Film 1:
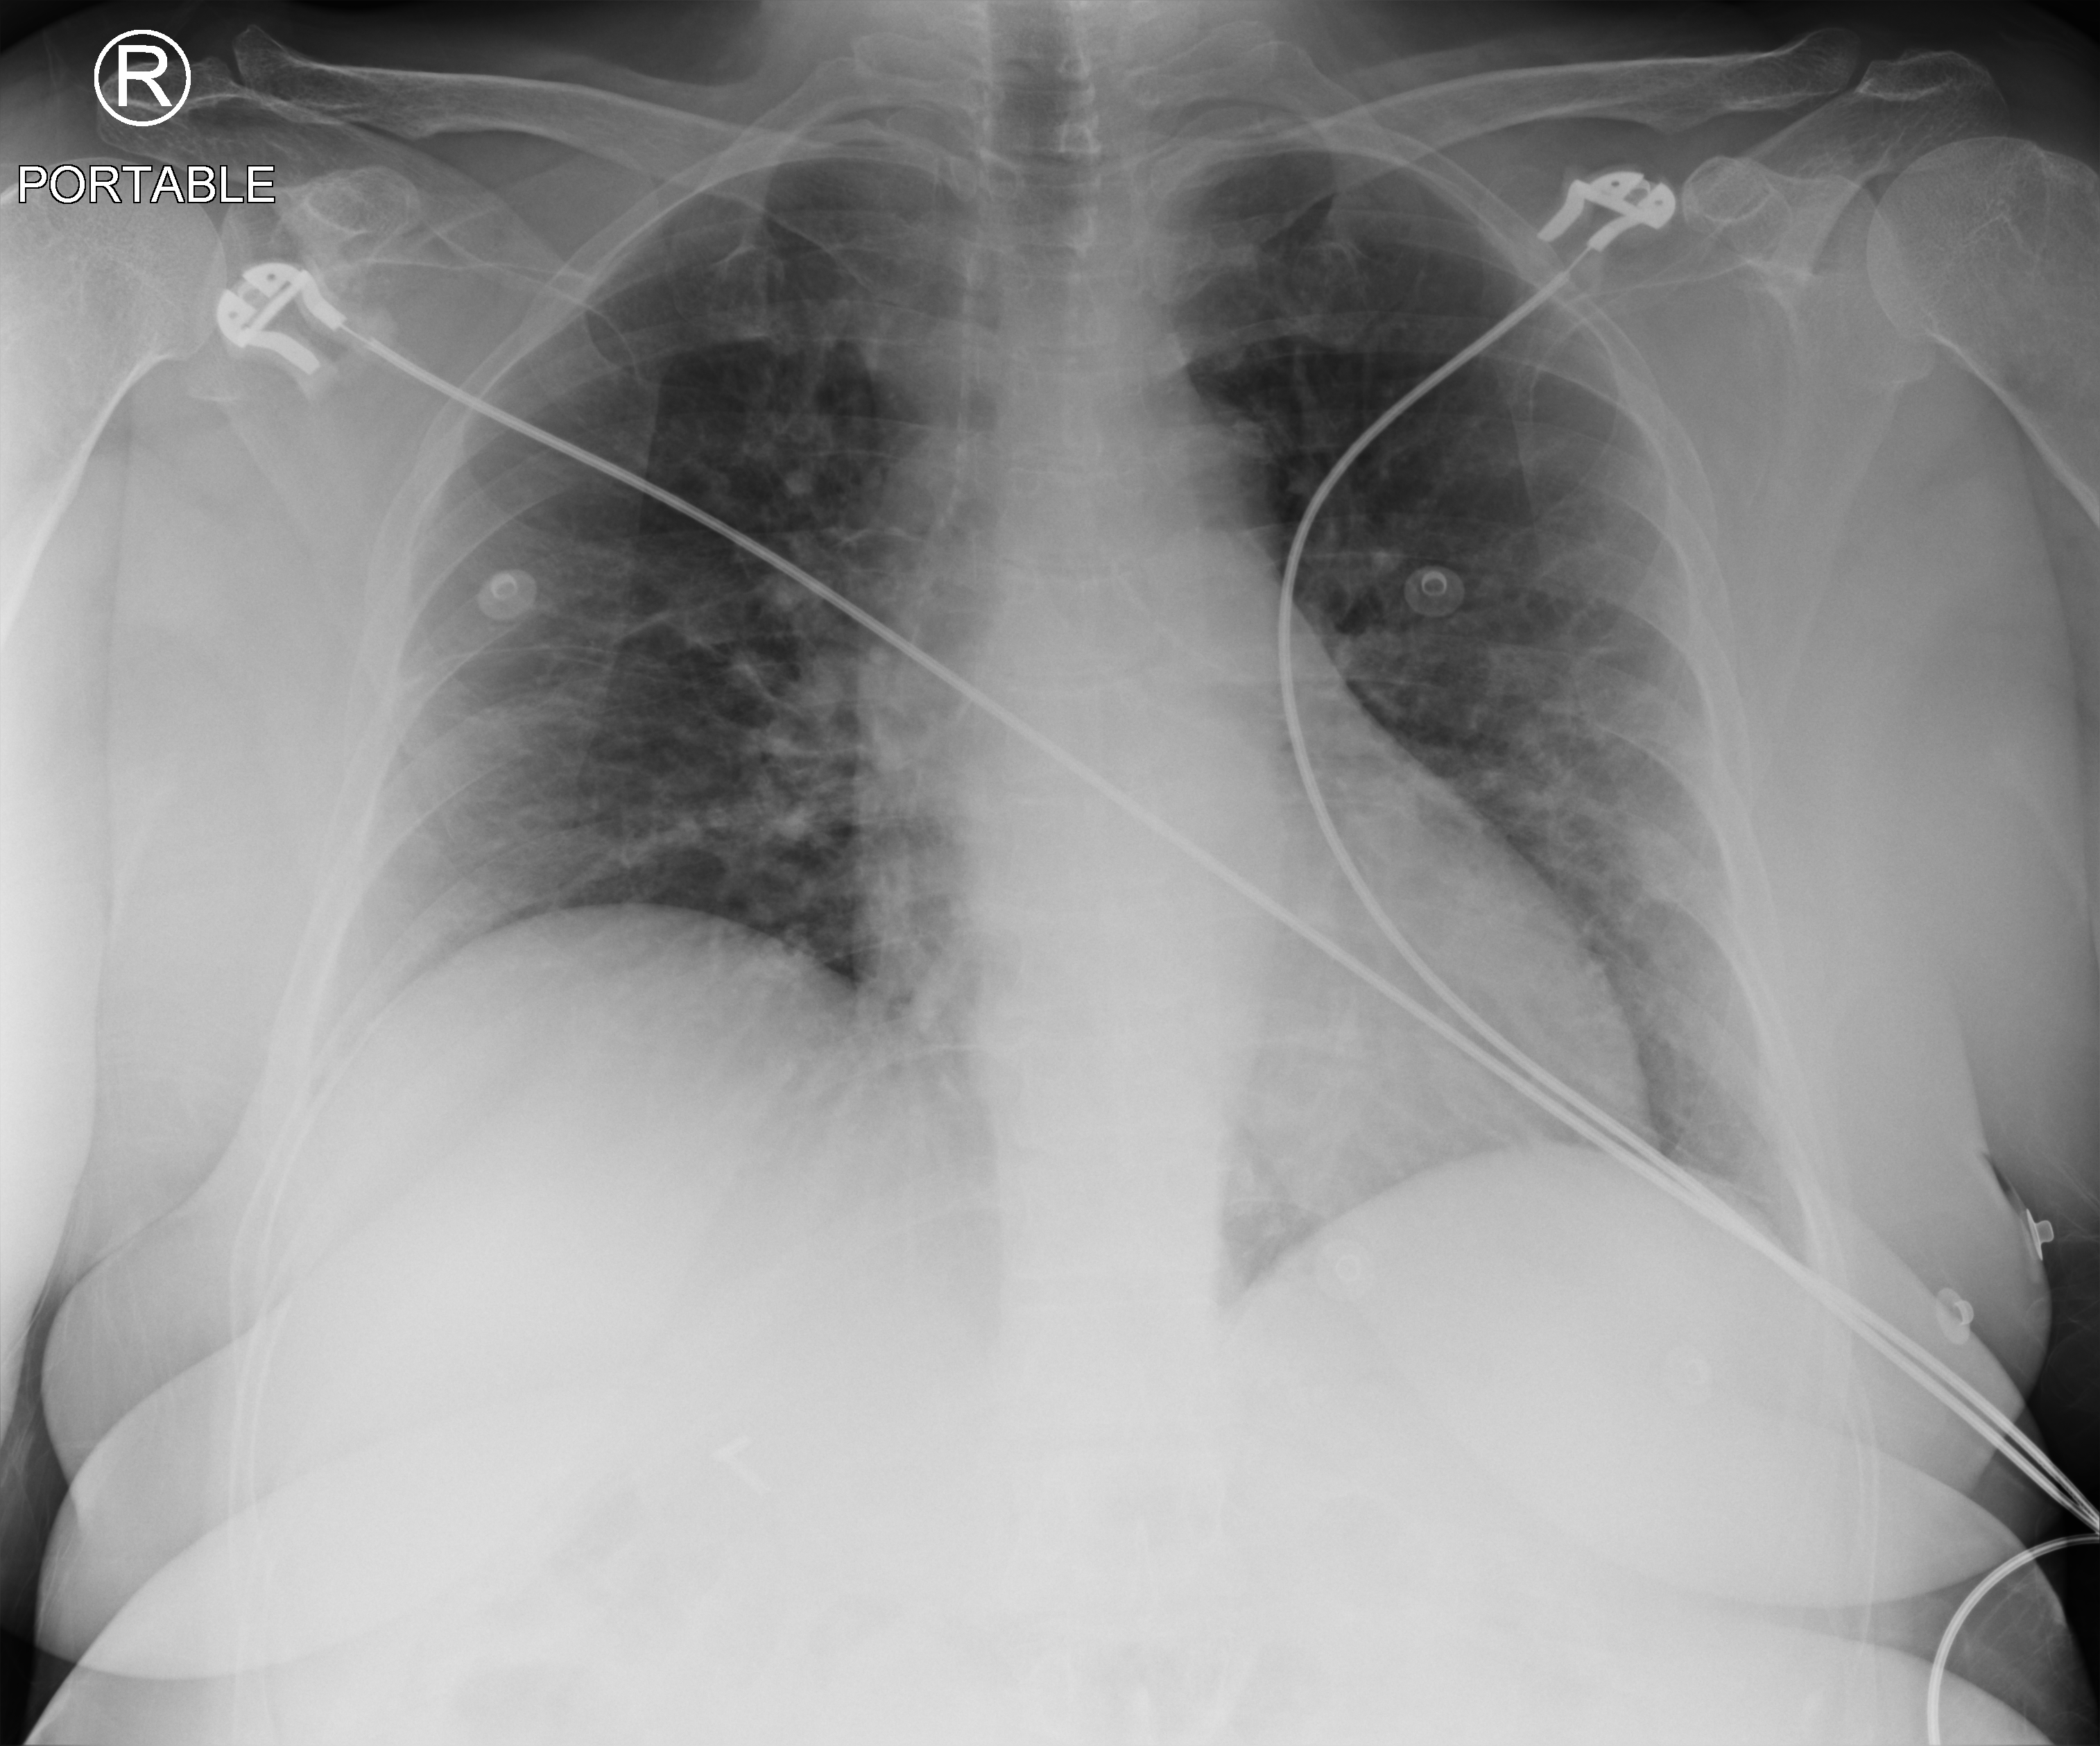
Chest X-ray, frontal view.
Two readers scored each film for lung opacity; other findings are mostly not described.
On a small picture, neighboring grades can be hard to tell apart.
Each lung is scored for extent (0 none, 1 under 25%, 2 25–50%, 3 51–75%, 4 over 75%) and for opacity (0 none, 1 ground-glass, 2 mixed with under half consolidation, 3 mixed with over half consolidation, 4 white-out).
Reader 1: extent right 0, left 1 (total 1); opacity right 0, left 1 (total 1).
Reader 2: extent right 0, left 1 (total 1); opacity right 0, left 1 (total 1).
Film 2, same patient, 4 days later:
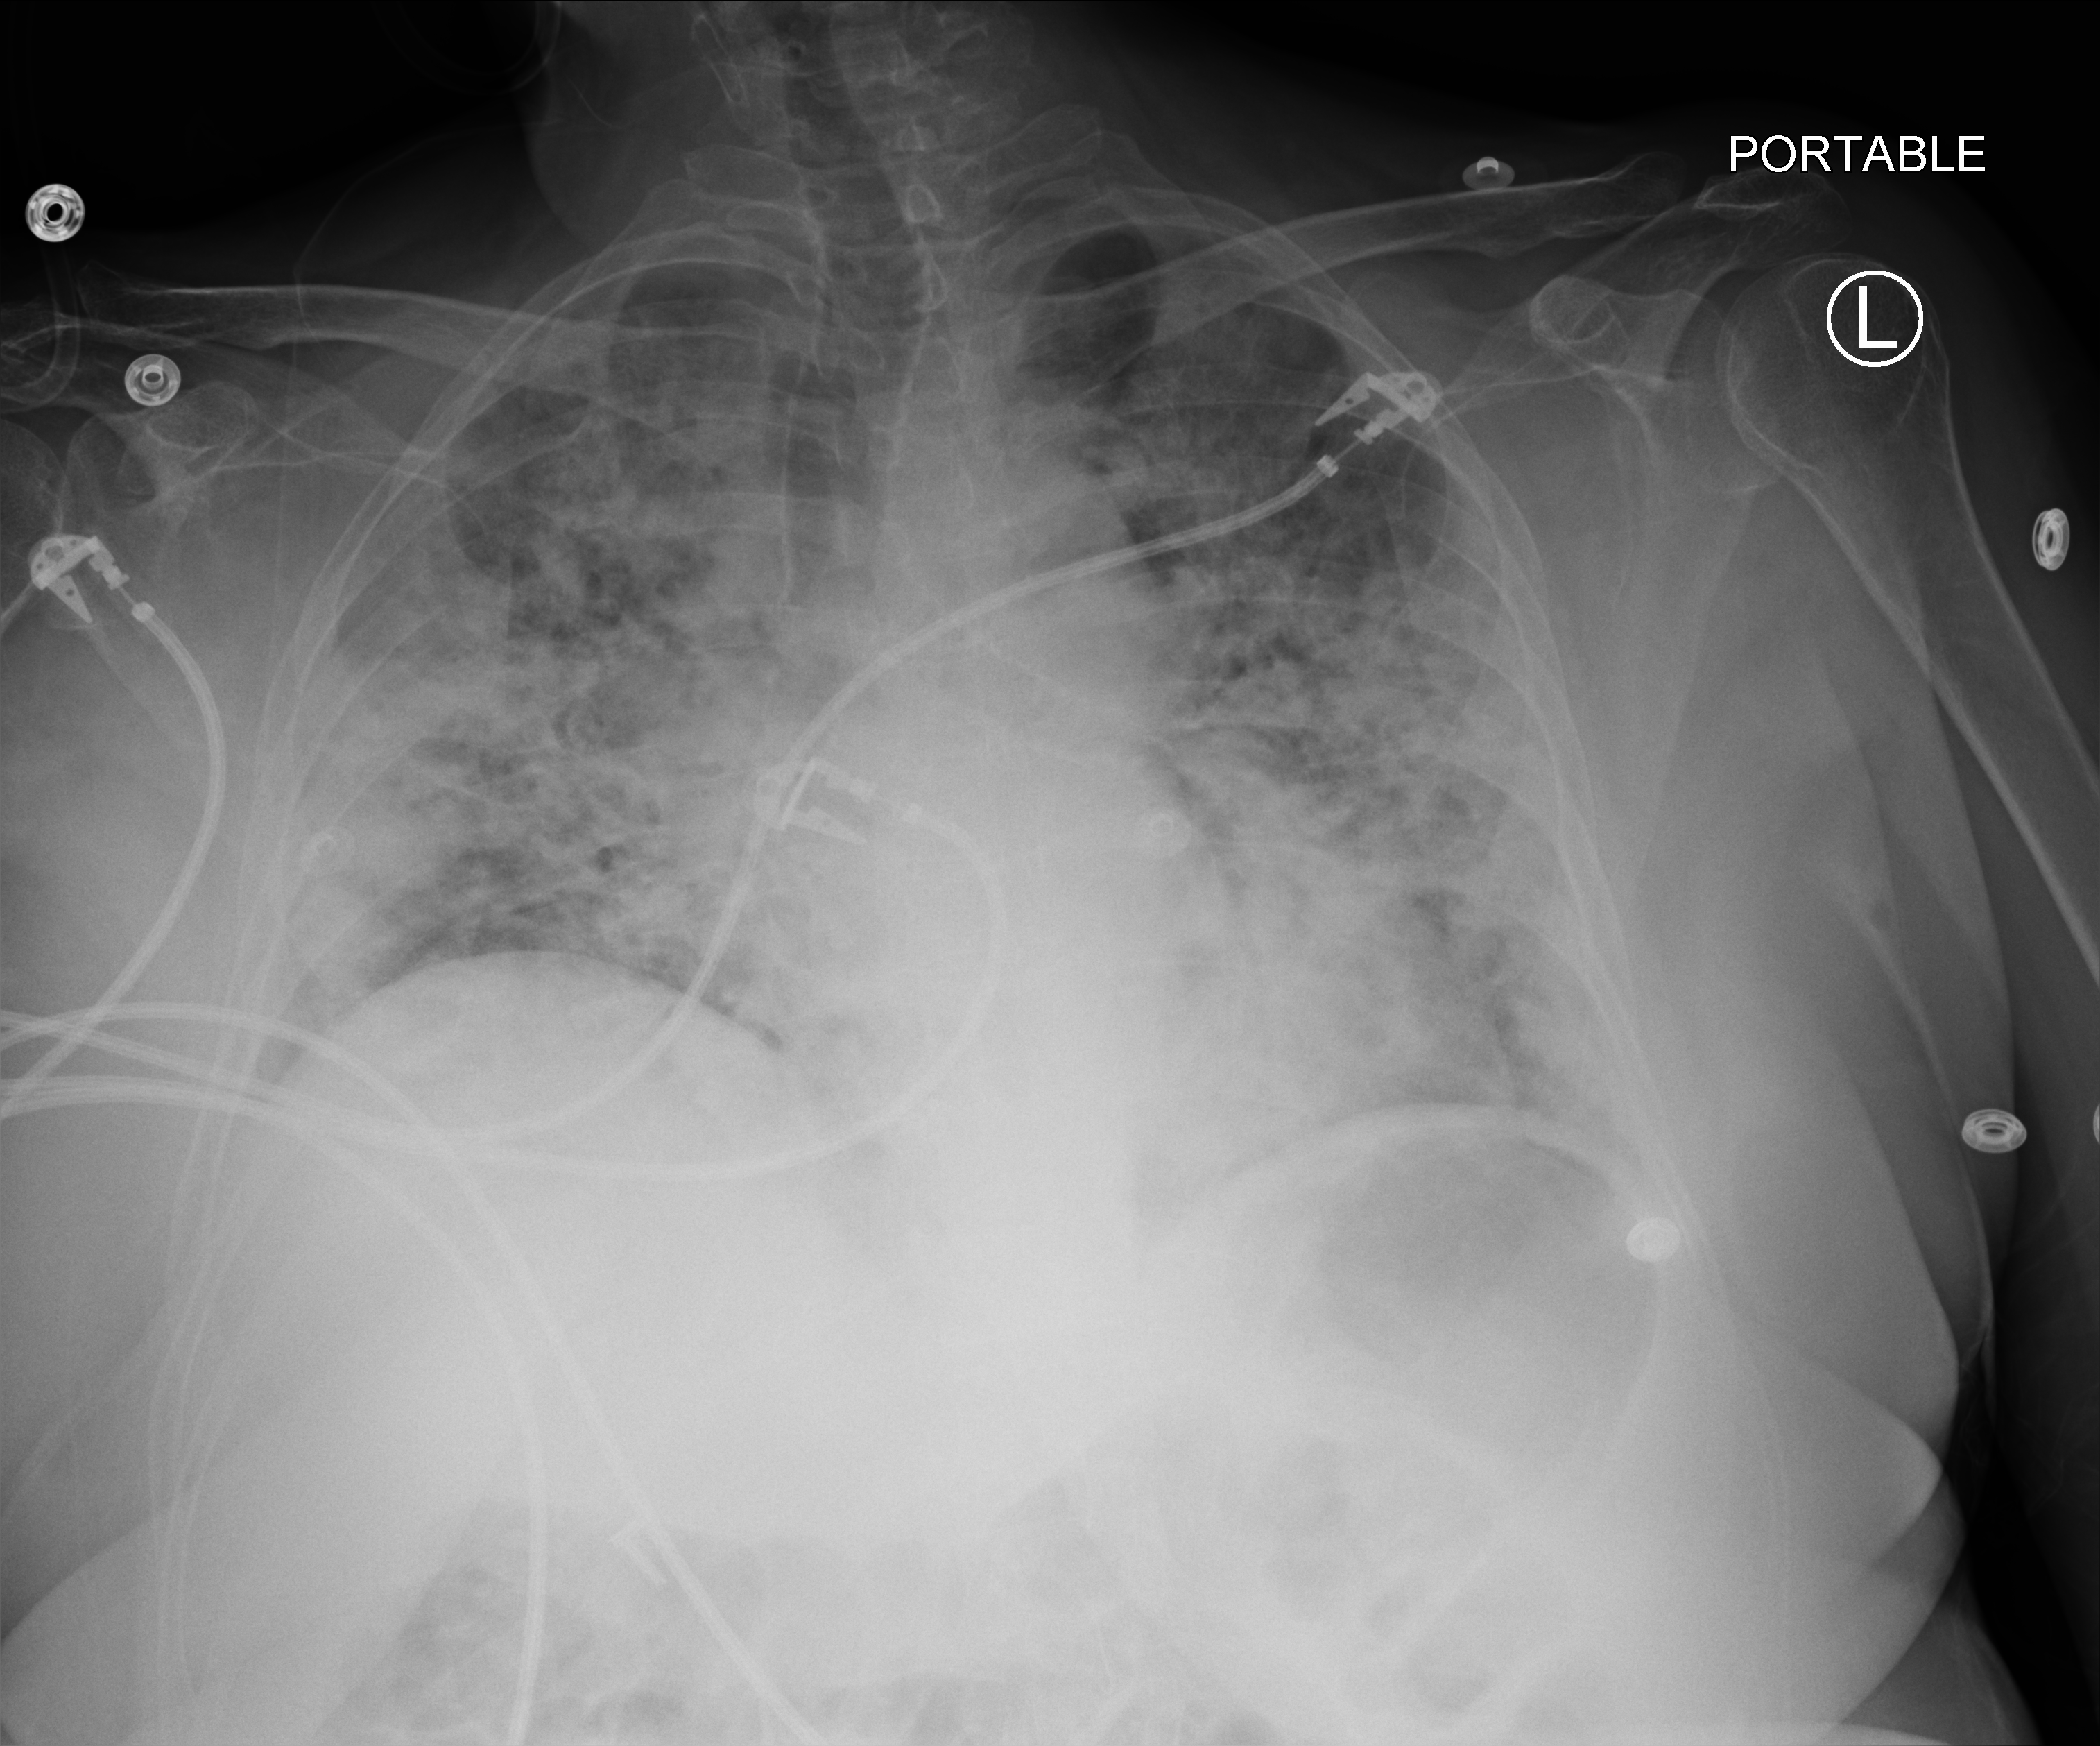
Reader 1: extent right 4, left 4 (total 8); opacity right 3, left 3 (total 6).
Reader 2: extent right 4, left 4 (total 8); opacity right 3, left 3 (total 6).
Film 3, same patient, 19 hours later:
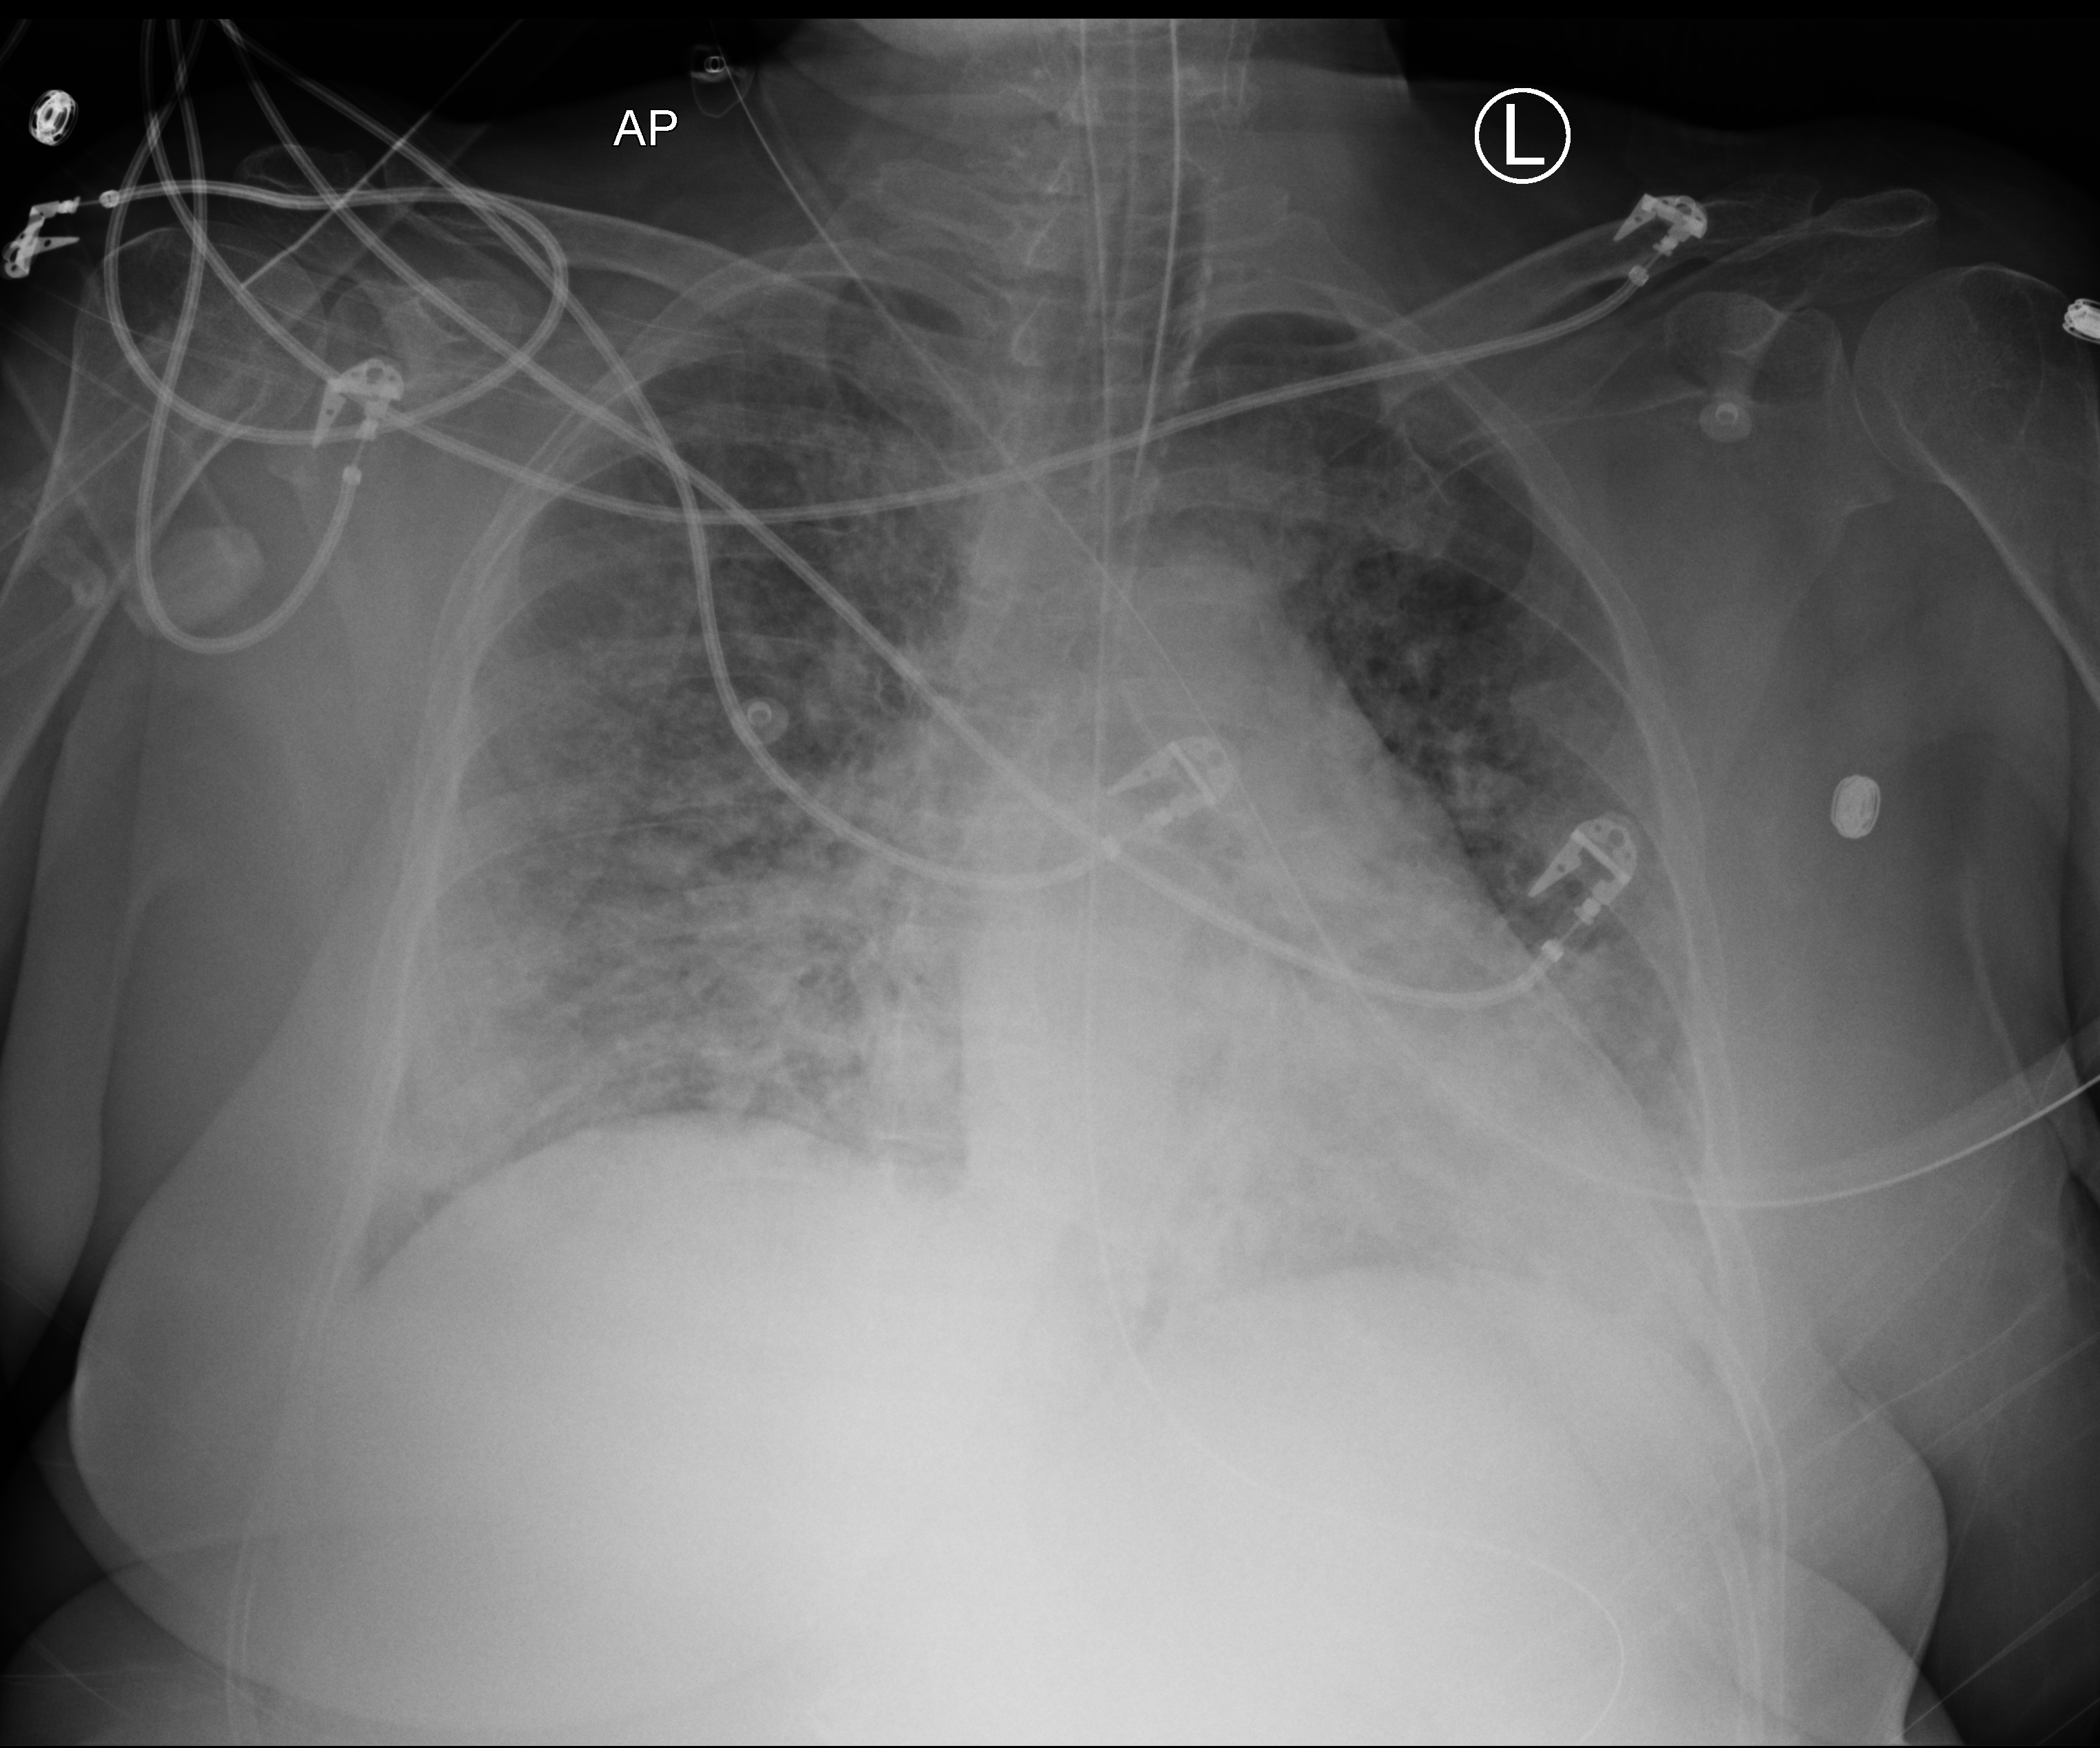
Reader 1: extent right 3, left 3 (total 6); opacity right 3, left 3 (total 6).
Reader 2: extent right 4, left 4 (total 8); opacity right 2, left 2 (total 4).
Mean total extent rose from 1 of 8 on the first film to 7 on the last.